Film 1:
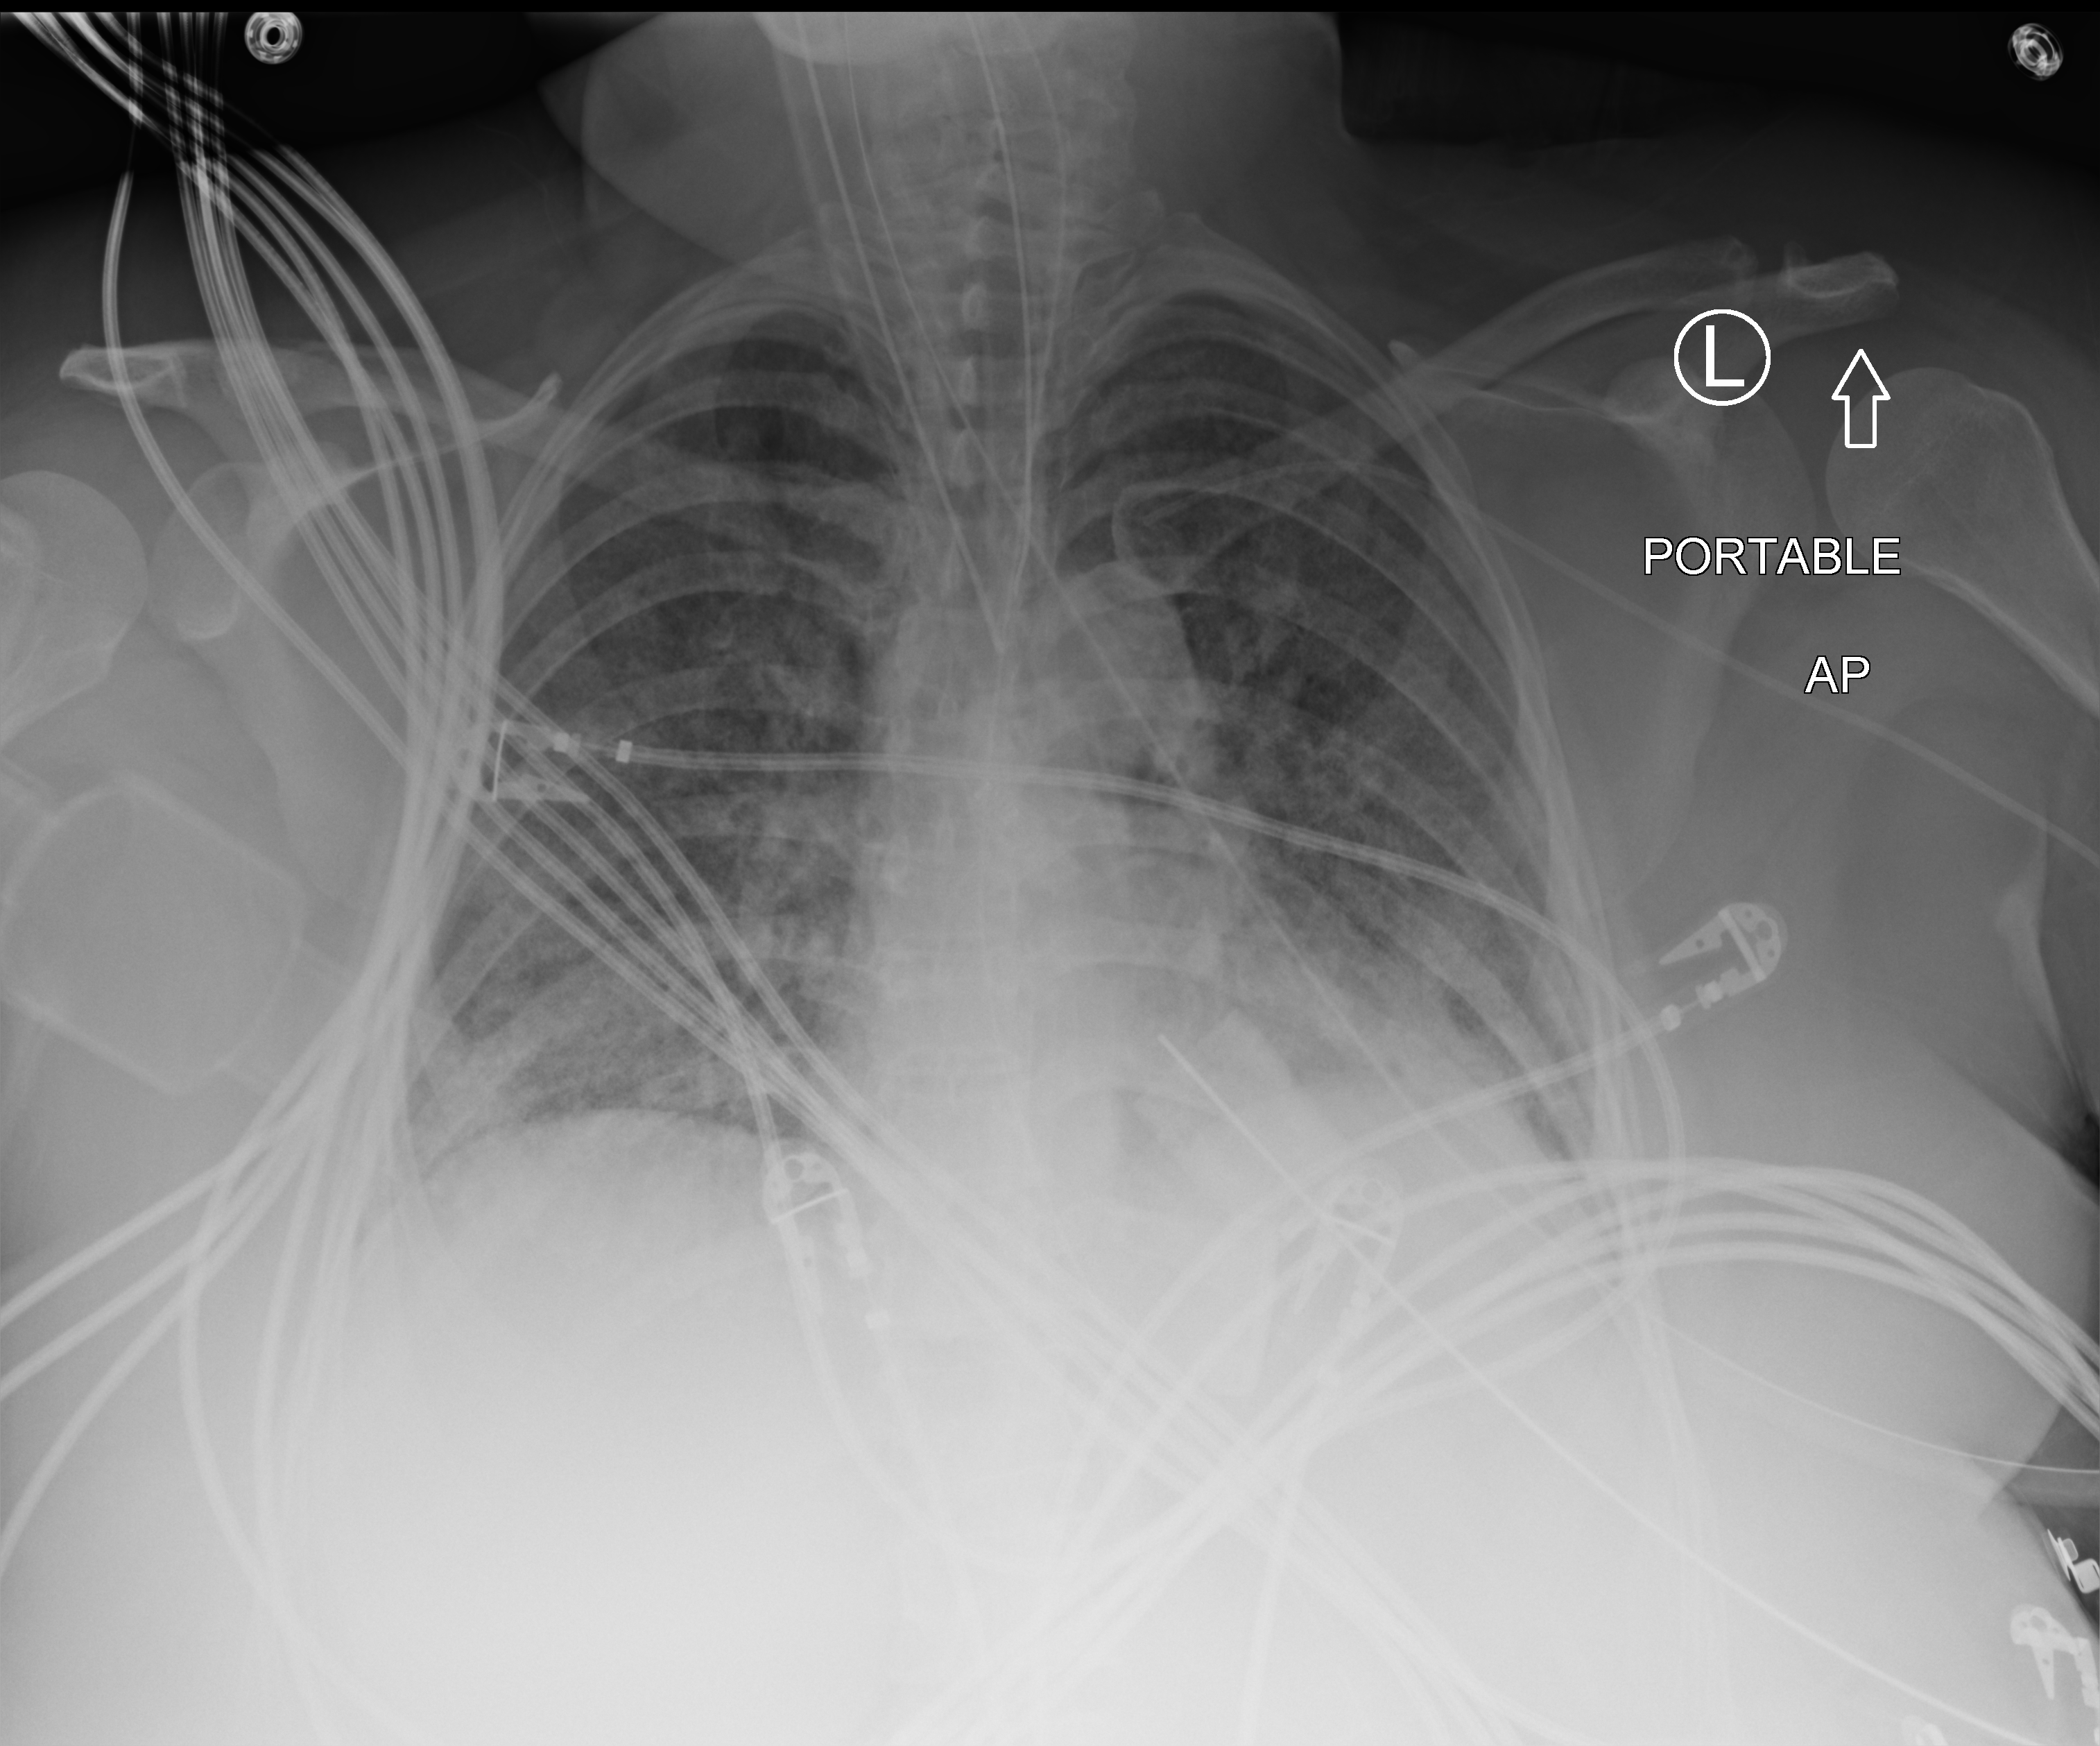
Chest X-ray, frontal view.
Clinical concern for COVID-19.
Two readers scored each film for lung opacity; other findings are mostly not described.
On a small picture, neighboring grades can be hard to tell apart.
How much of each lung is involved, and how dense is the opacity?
Right lung: ground-glass opacity, involving over 75%. Left lung: ground-glass opacity, involving over 75%.
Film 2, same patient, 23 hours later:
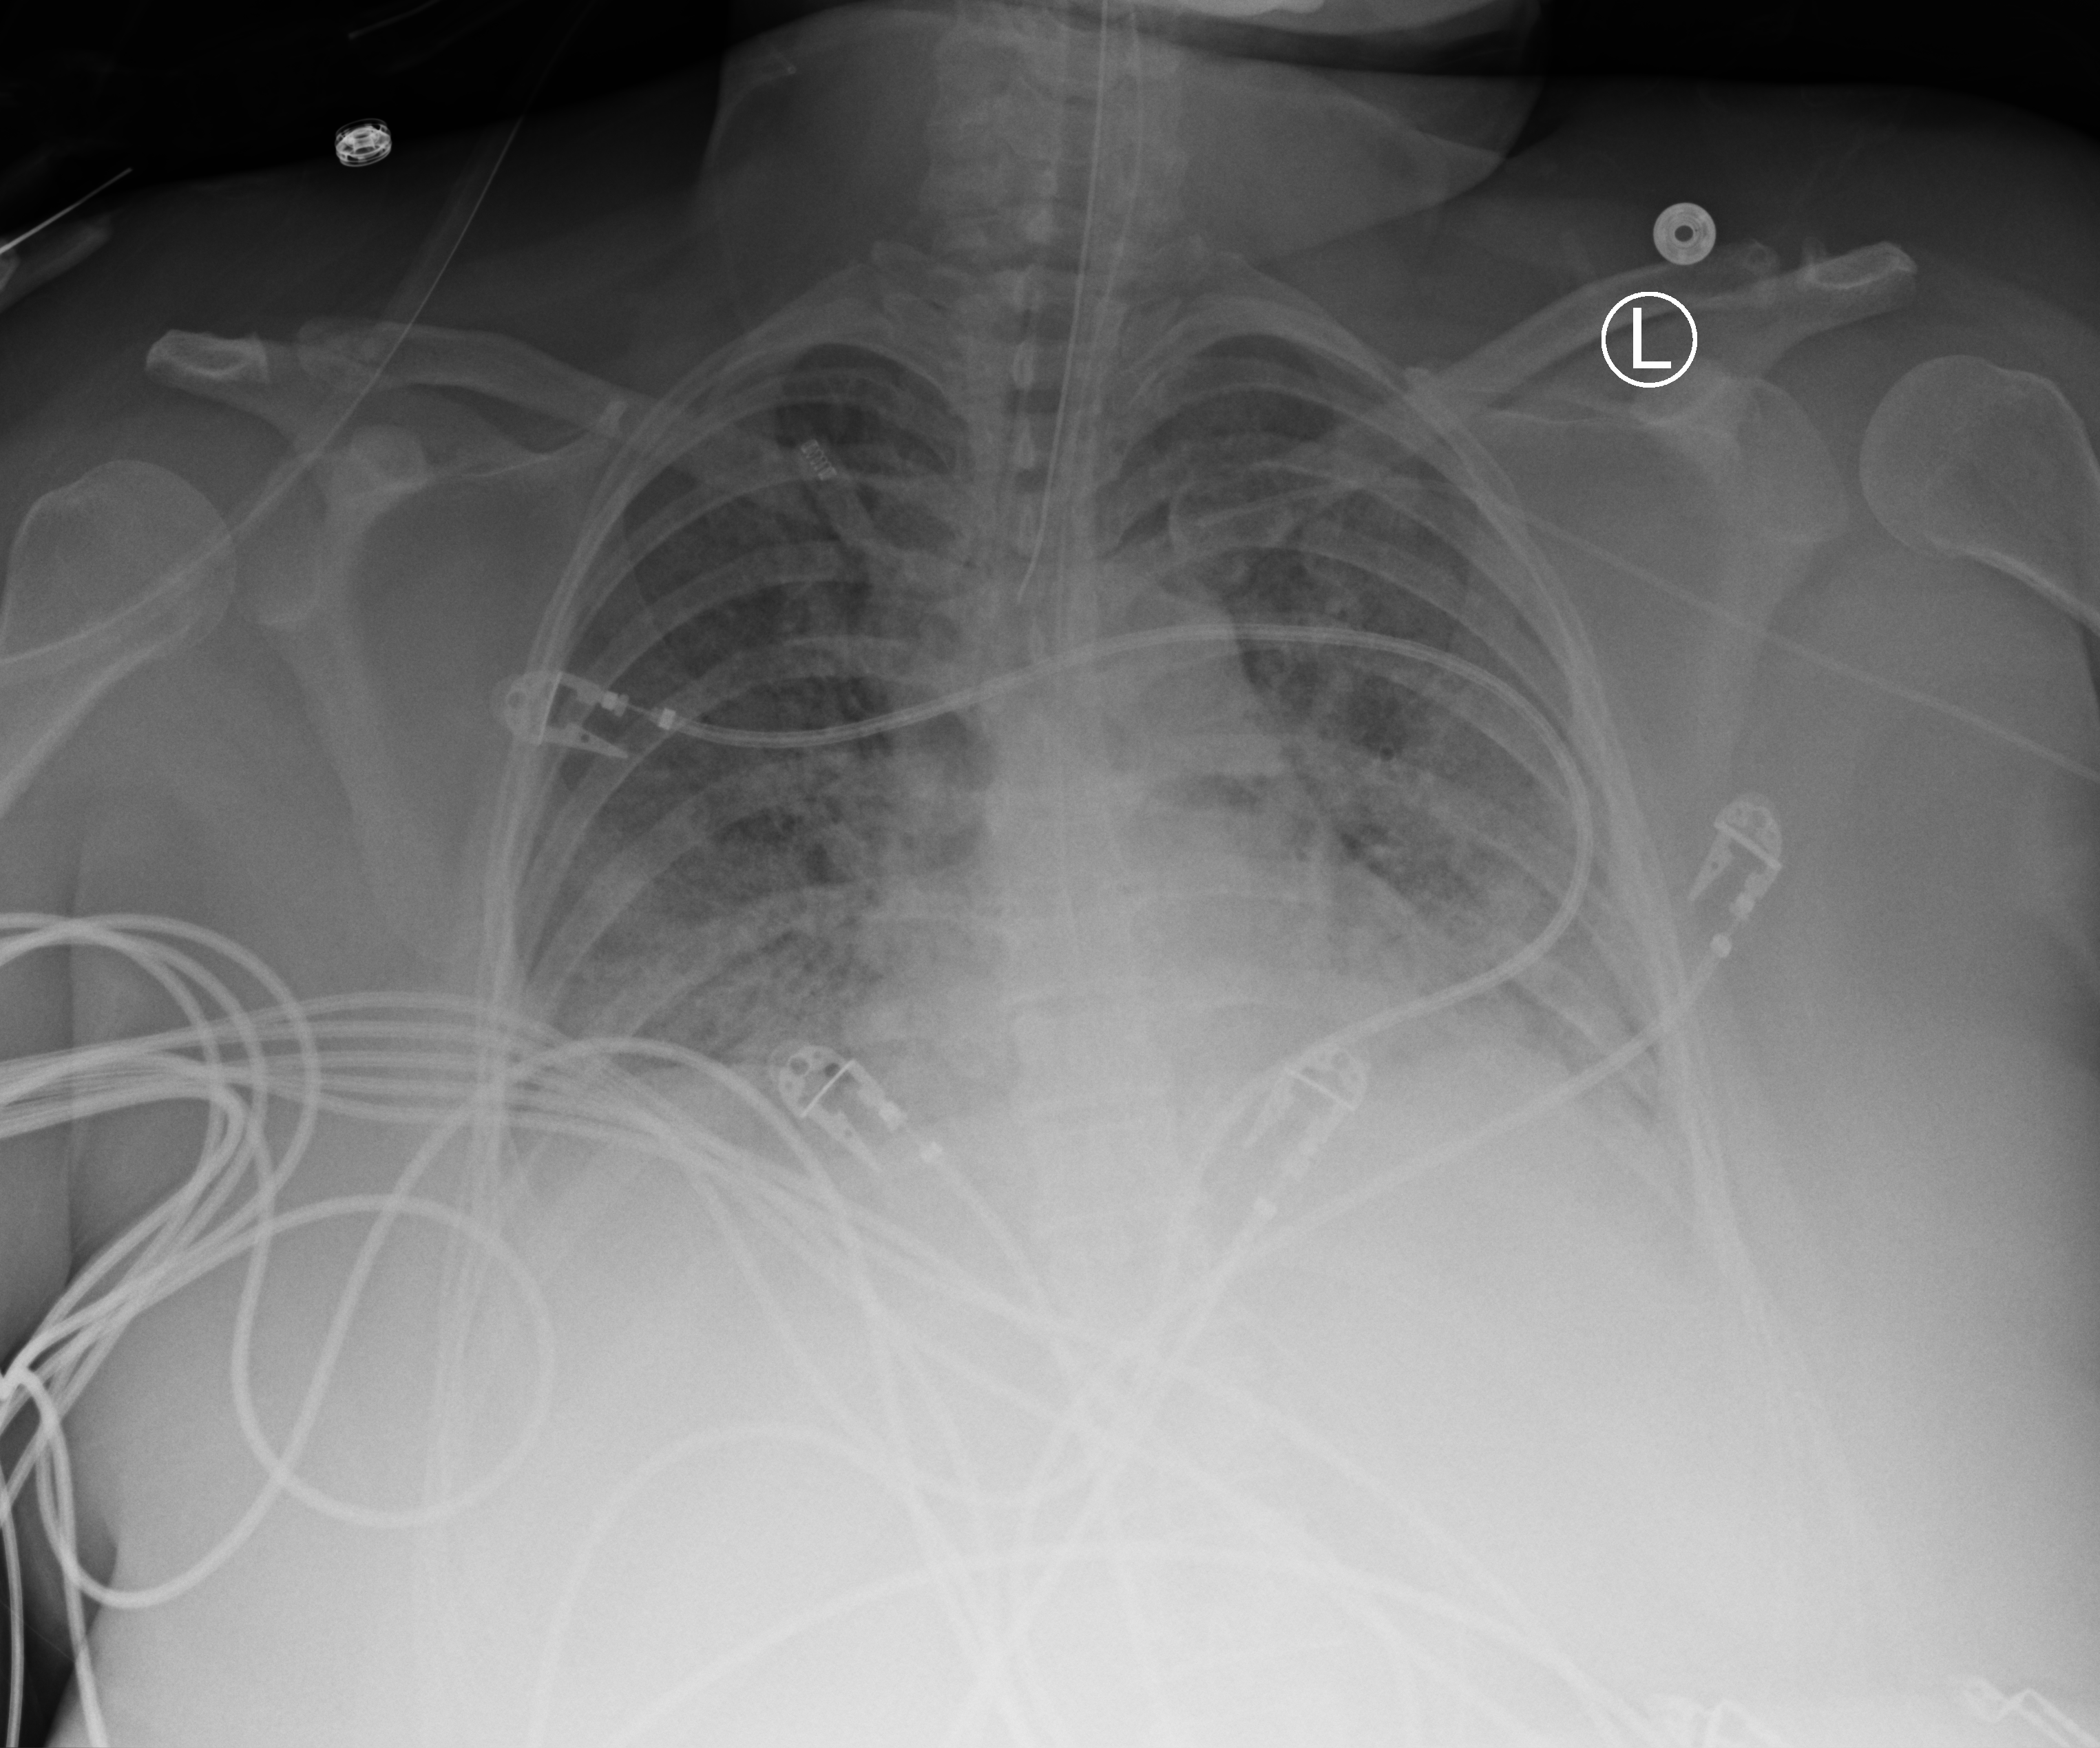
Right lung: ground-glass opacity, involving over 75%. Left lung: ground-glass opacity, involving over 75%.
The first and last films have the same mean total extent, 8 of 8.